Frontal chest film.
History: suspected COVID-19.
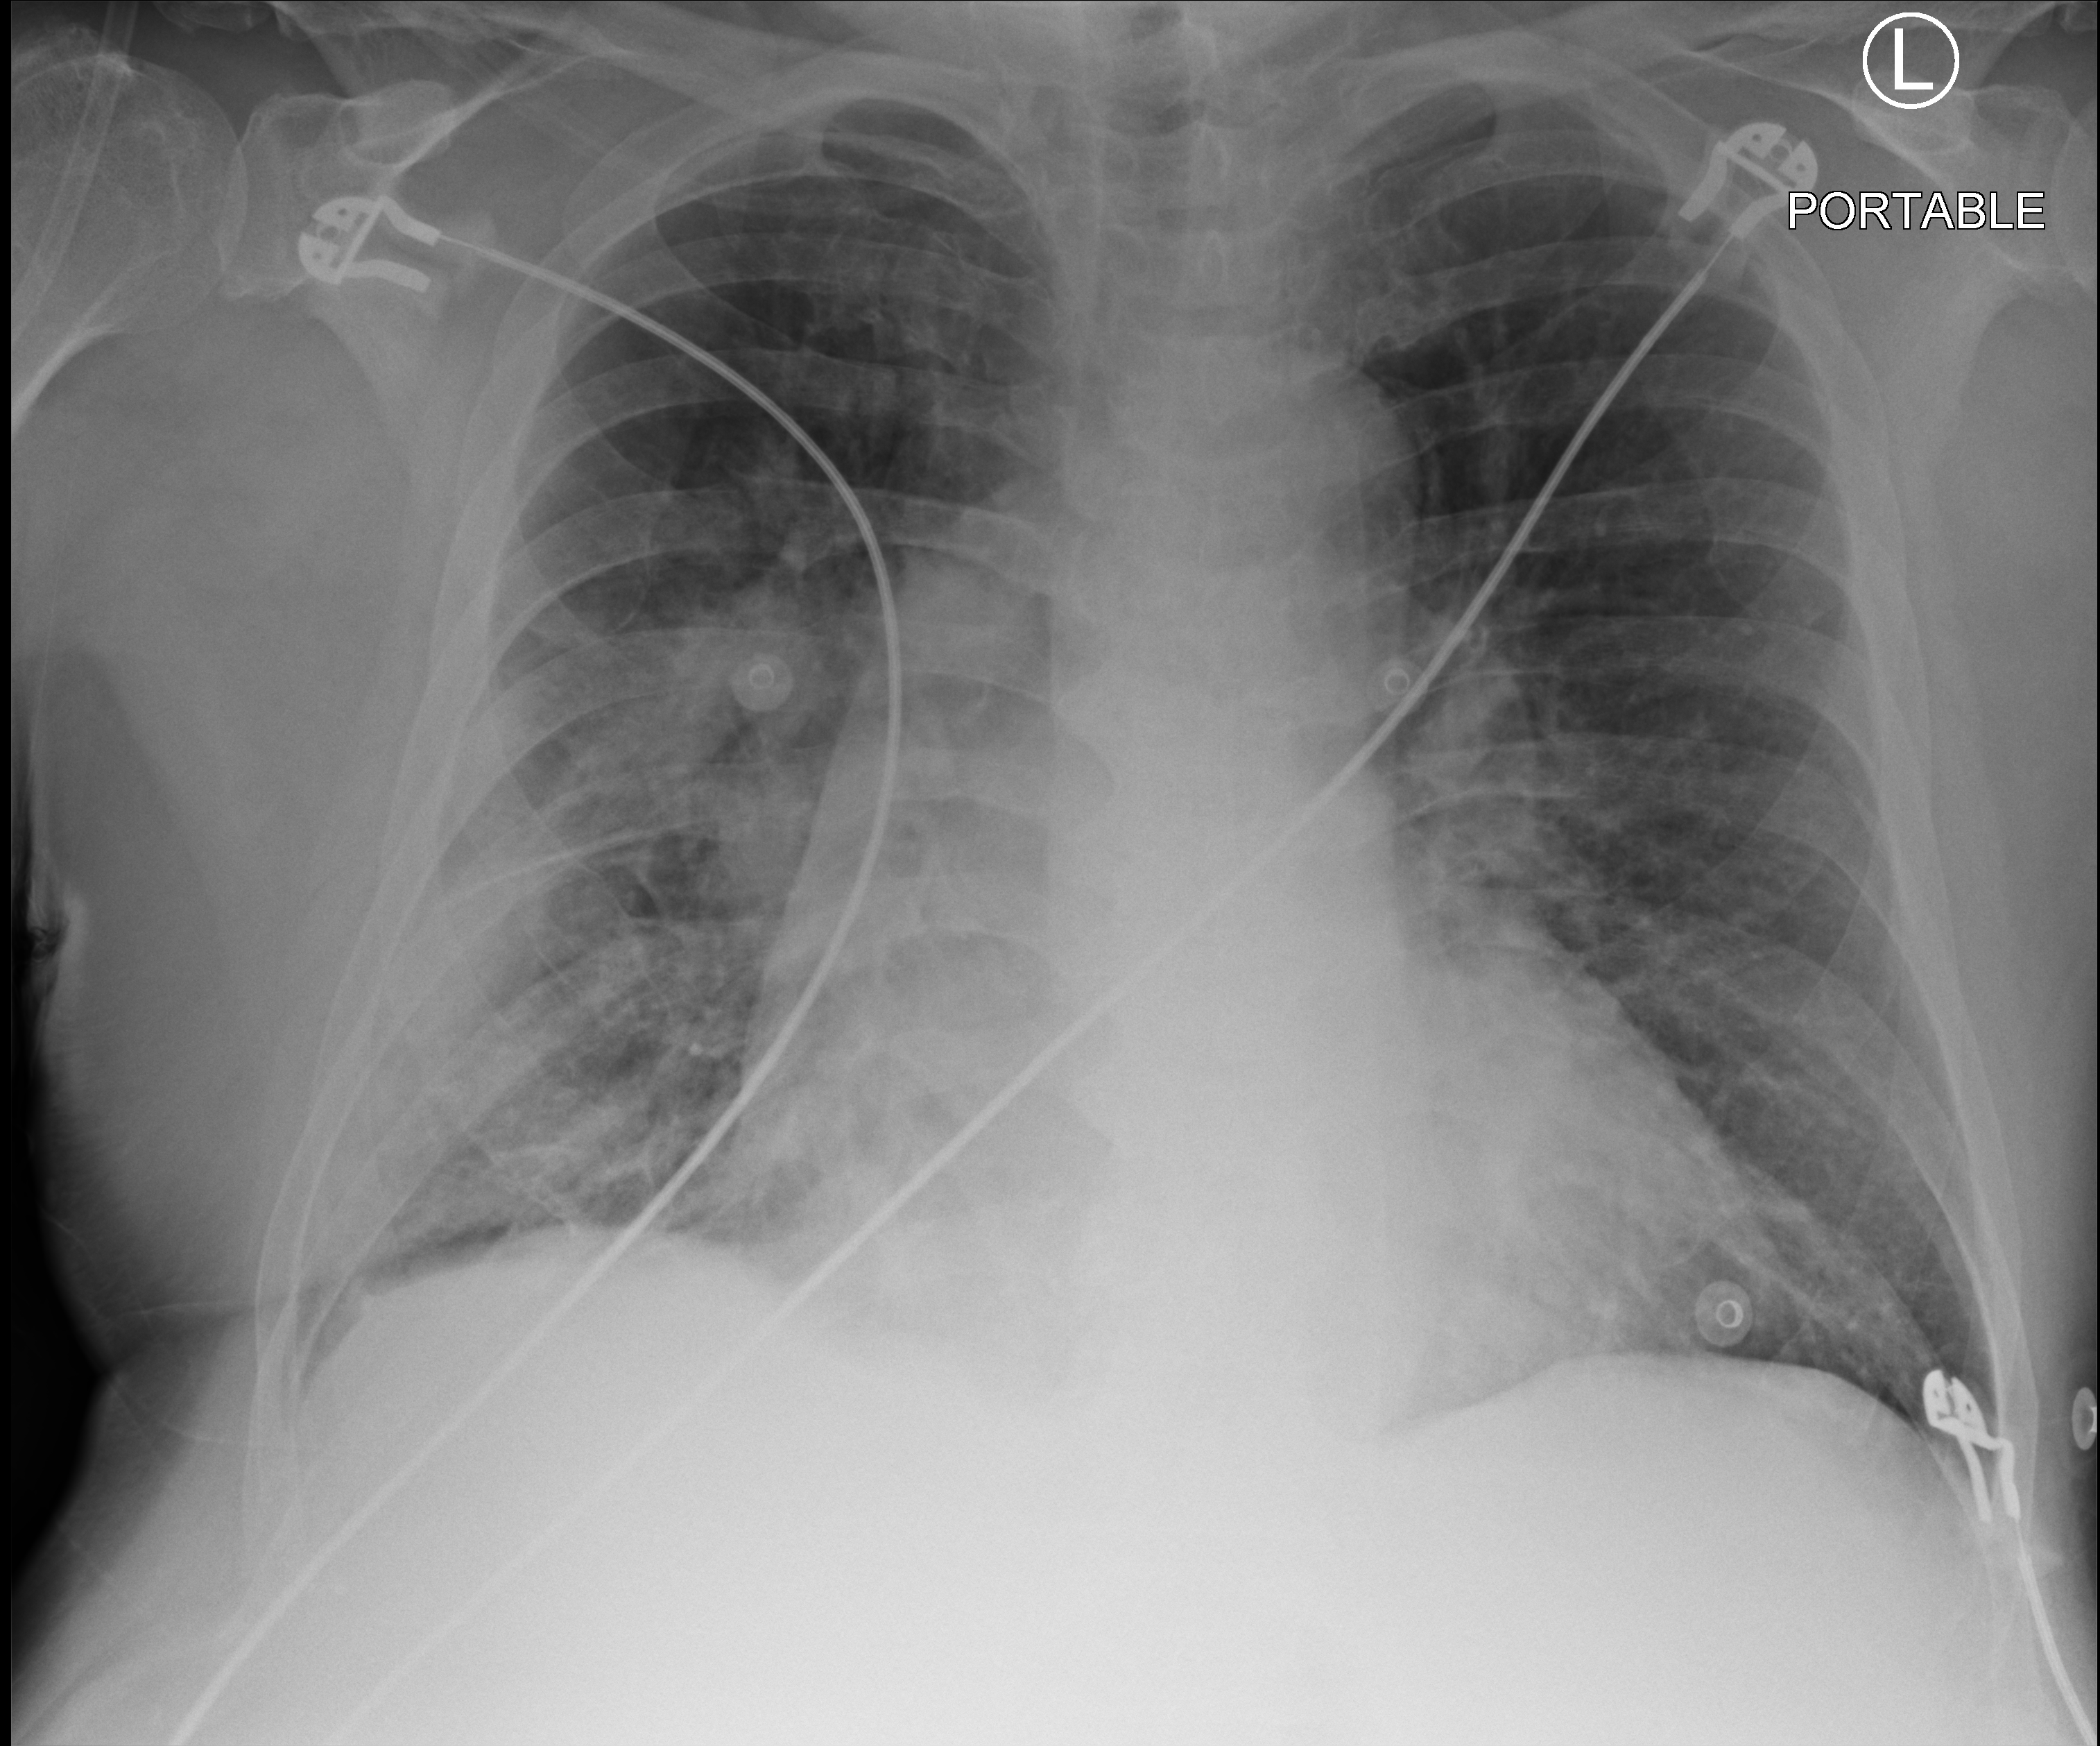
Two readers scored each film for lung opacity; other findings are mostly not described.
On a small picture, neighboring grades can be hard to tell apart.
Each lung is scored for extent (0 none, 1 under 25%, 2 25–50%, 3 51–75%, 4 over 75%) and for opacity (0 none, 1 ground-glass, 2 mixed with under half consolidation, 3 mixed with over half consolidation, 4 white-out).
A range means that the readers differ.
Right lung extent 3, opacity 2–3; left lung extent 1–2, opacity 1–2. Mean totals: extent 4.5 of 8, opacity 4 of 8.